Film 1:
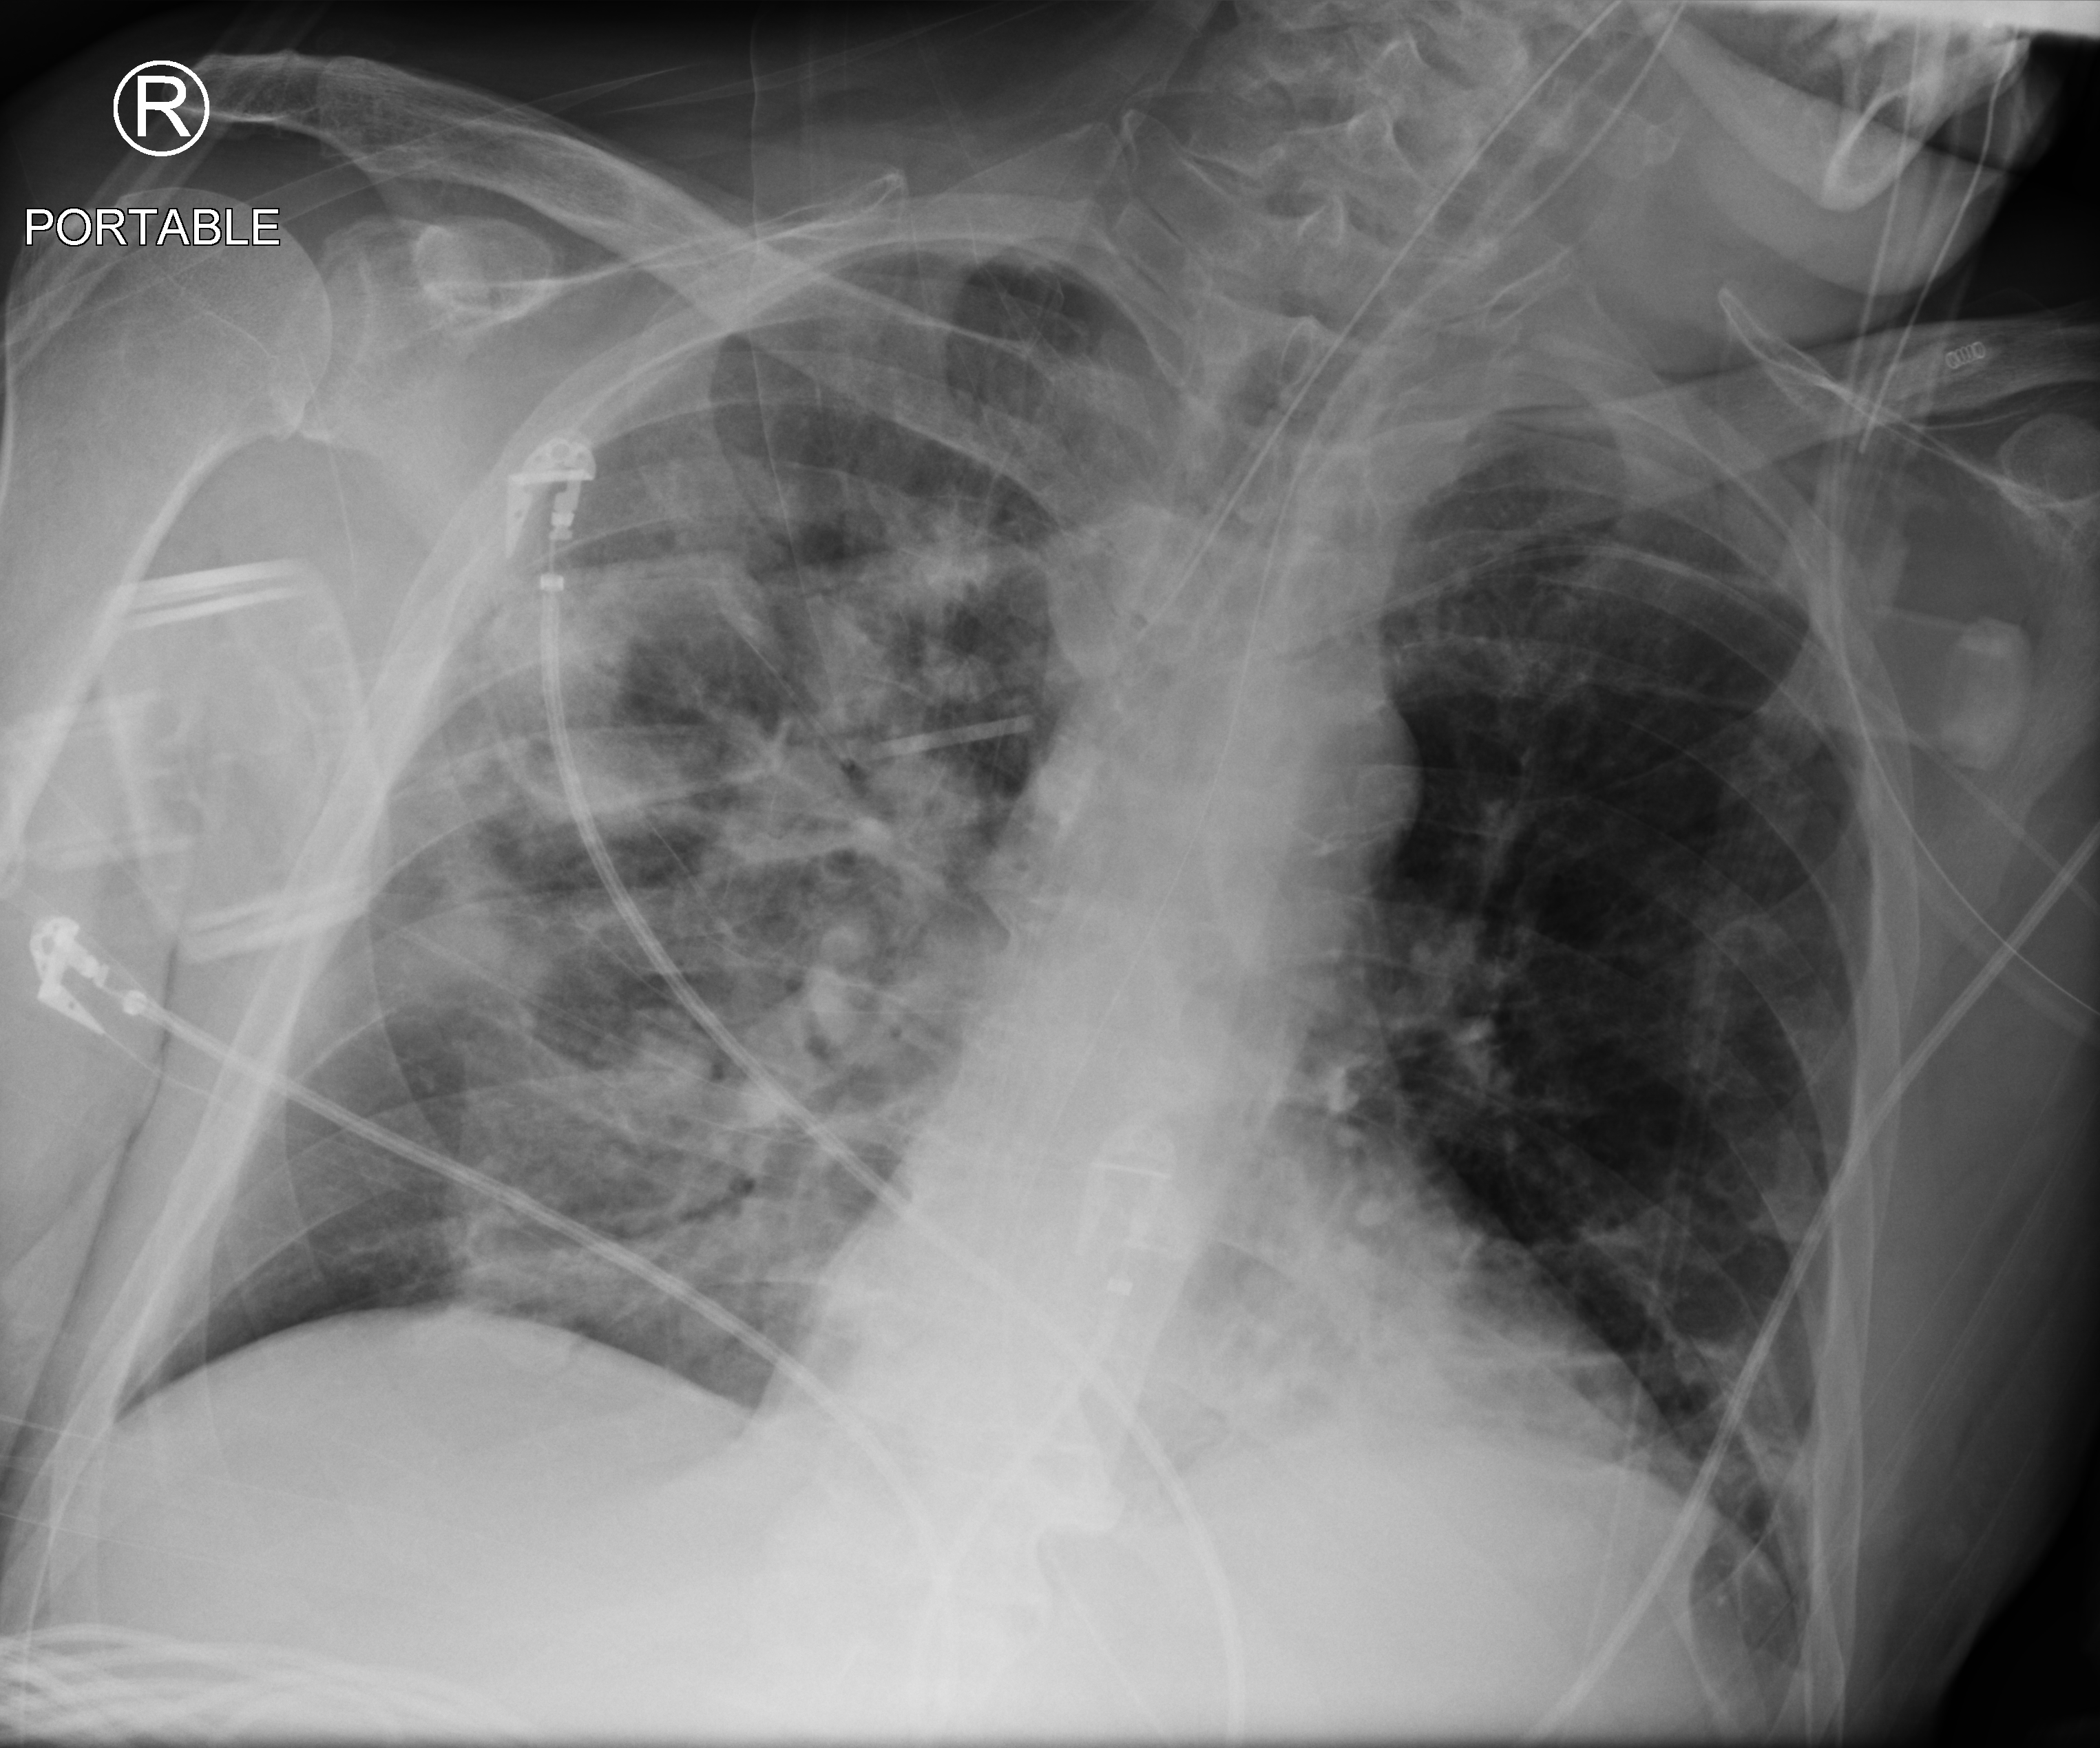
Frontal chest radiograph.
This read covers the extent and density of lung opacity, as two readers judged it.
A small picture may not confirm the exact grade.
Right lung: mixed opacity, mostly consolidation, involving over 75%. Left lung: mixed opacity, mostly ground-glass, involving 51–75%.
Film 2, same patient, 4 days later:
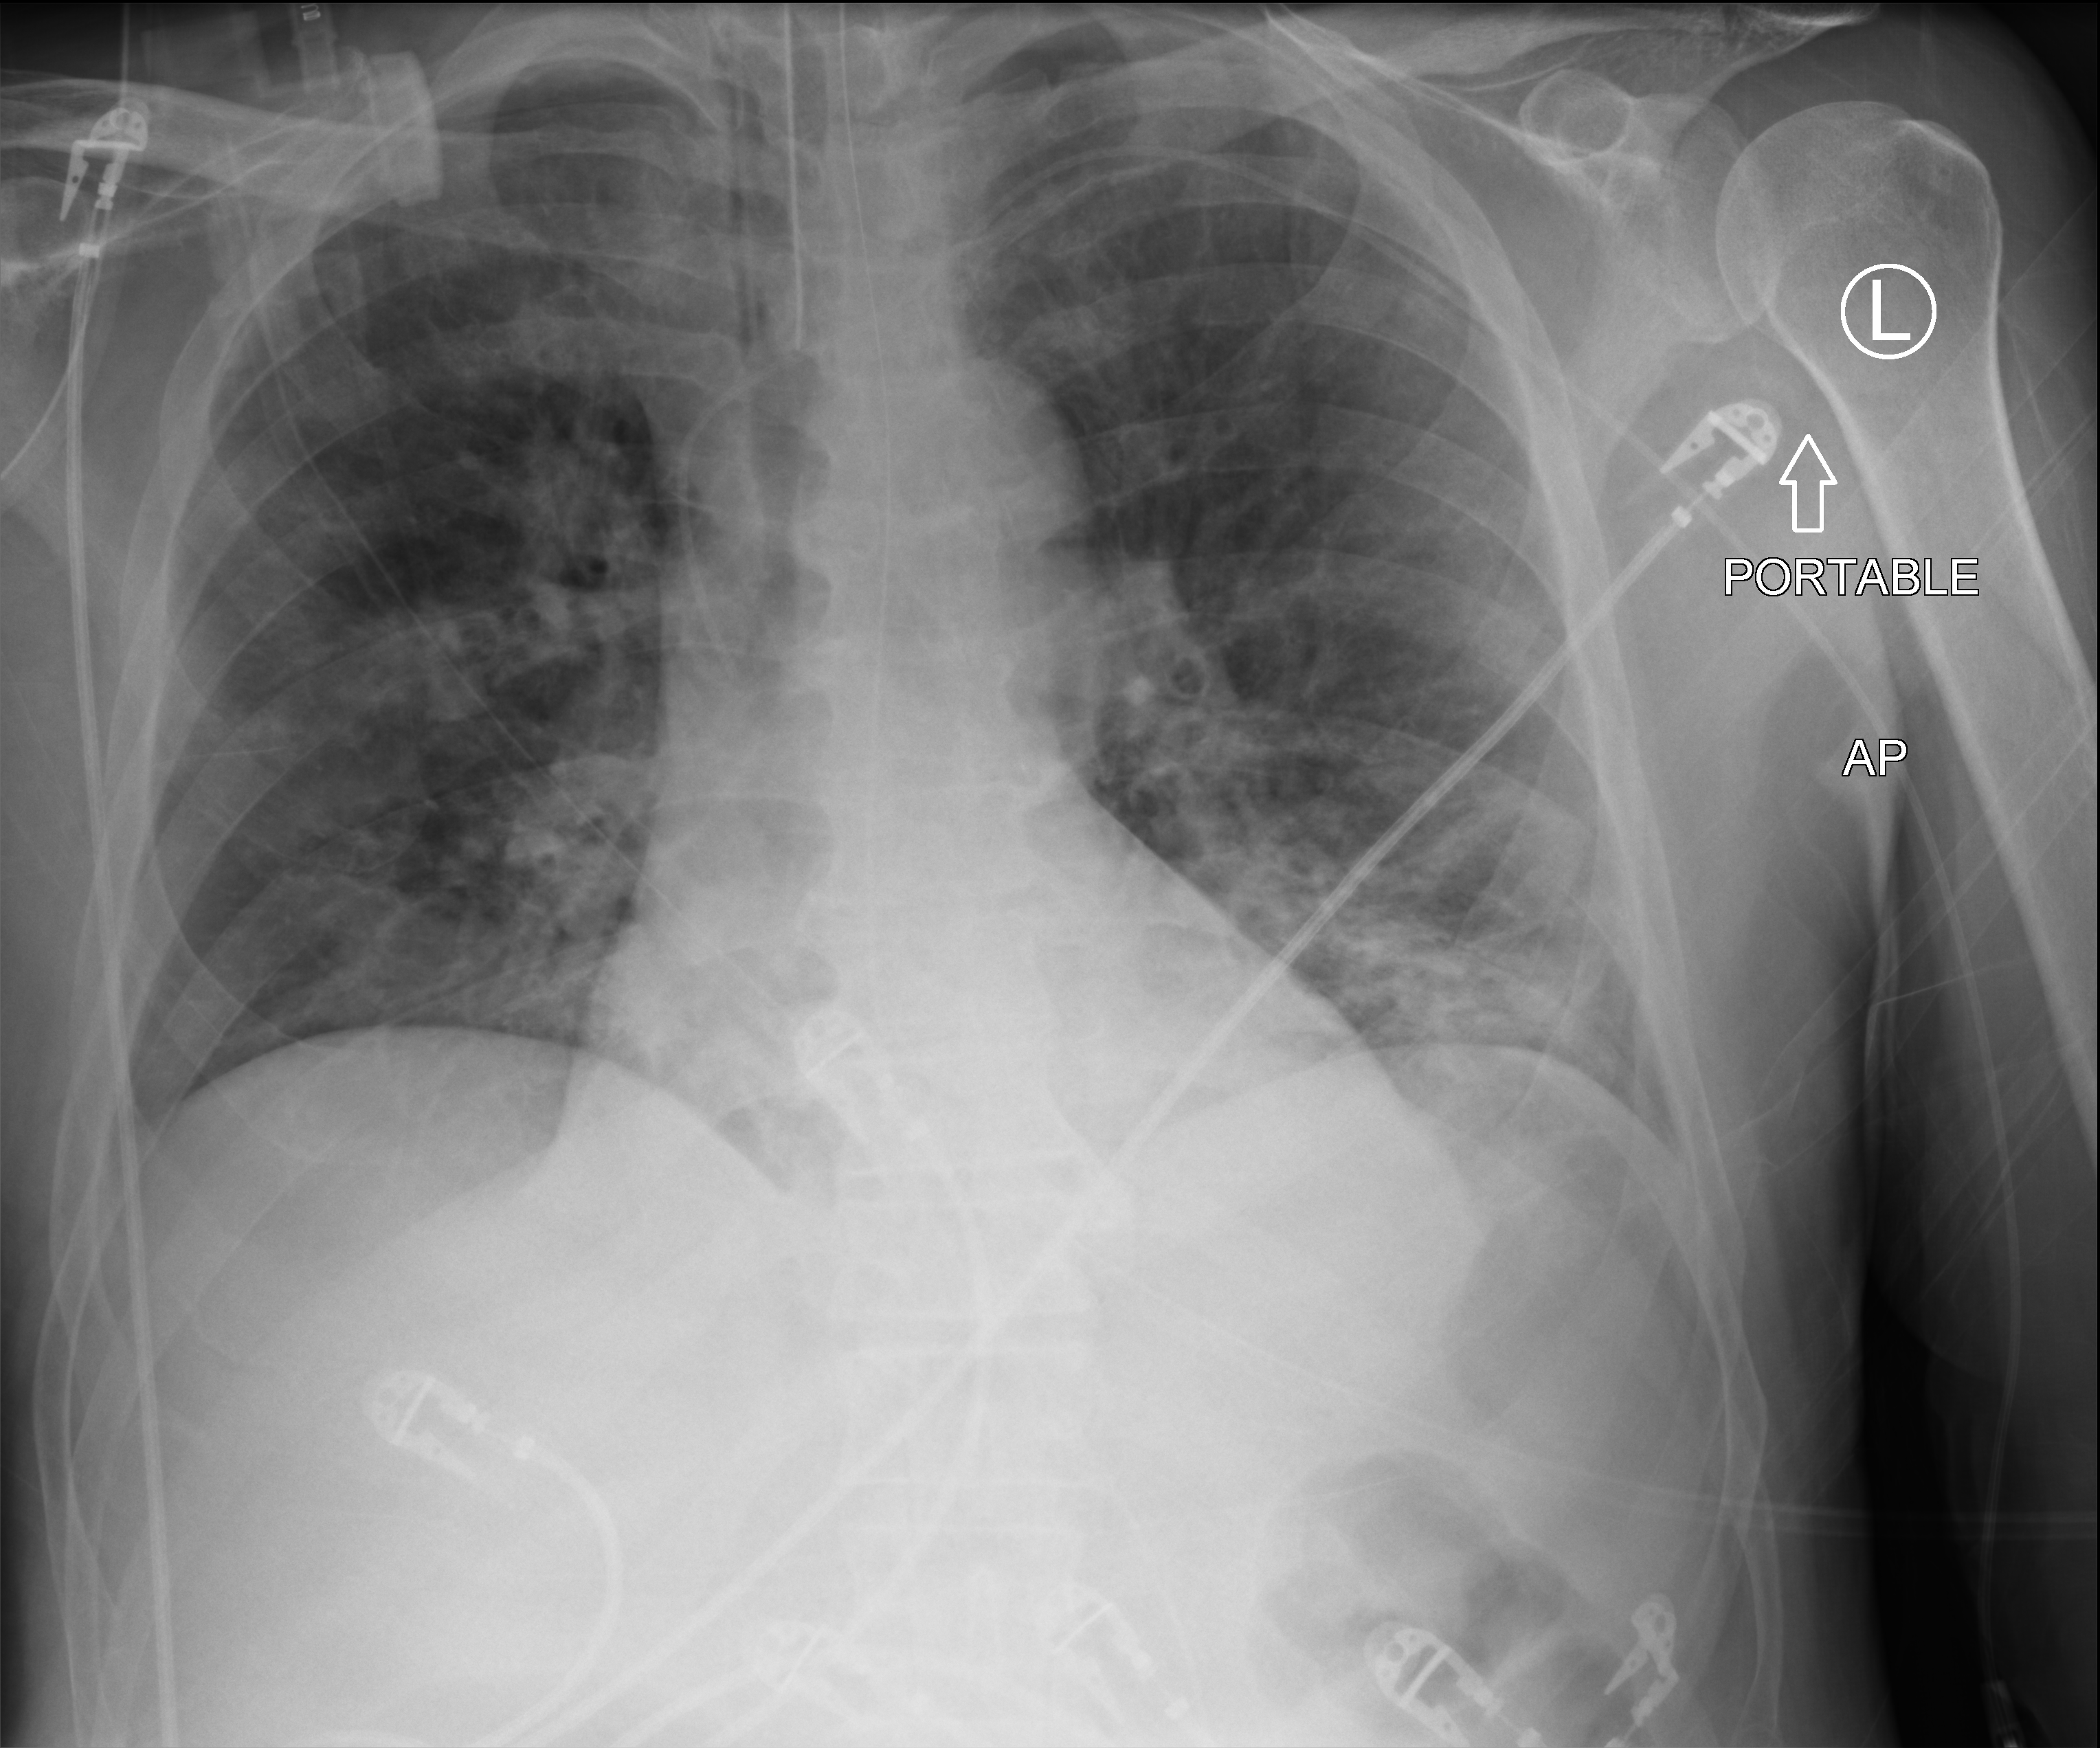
Right lung: mixed opacity, mostly ground-glass, involving over 75%. Left lung: mixed opacity, mostly ground-glass, involving 51–75%.
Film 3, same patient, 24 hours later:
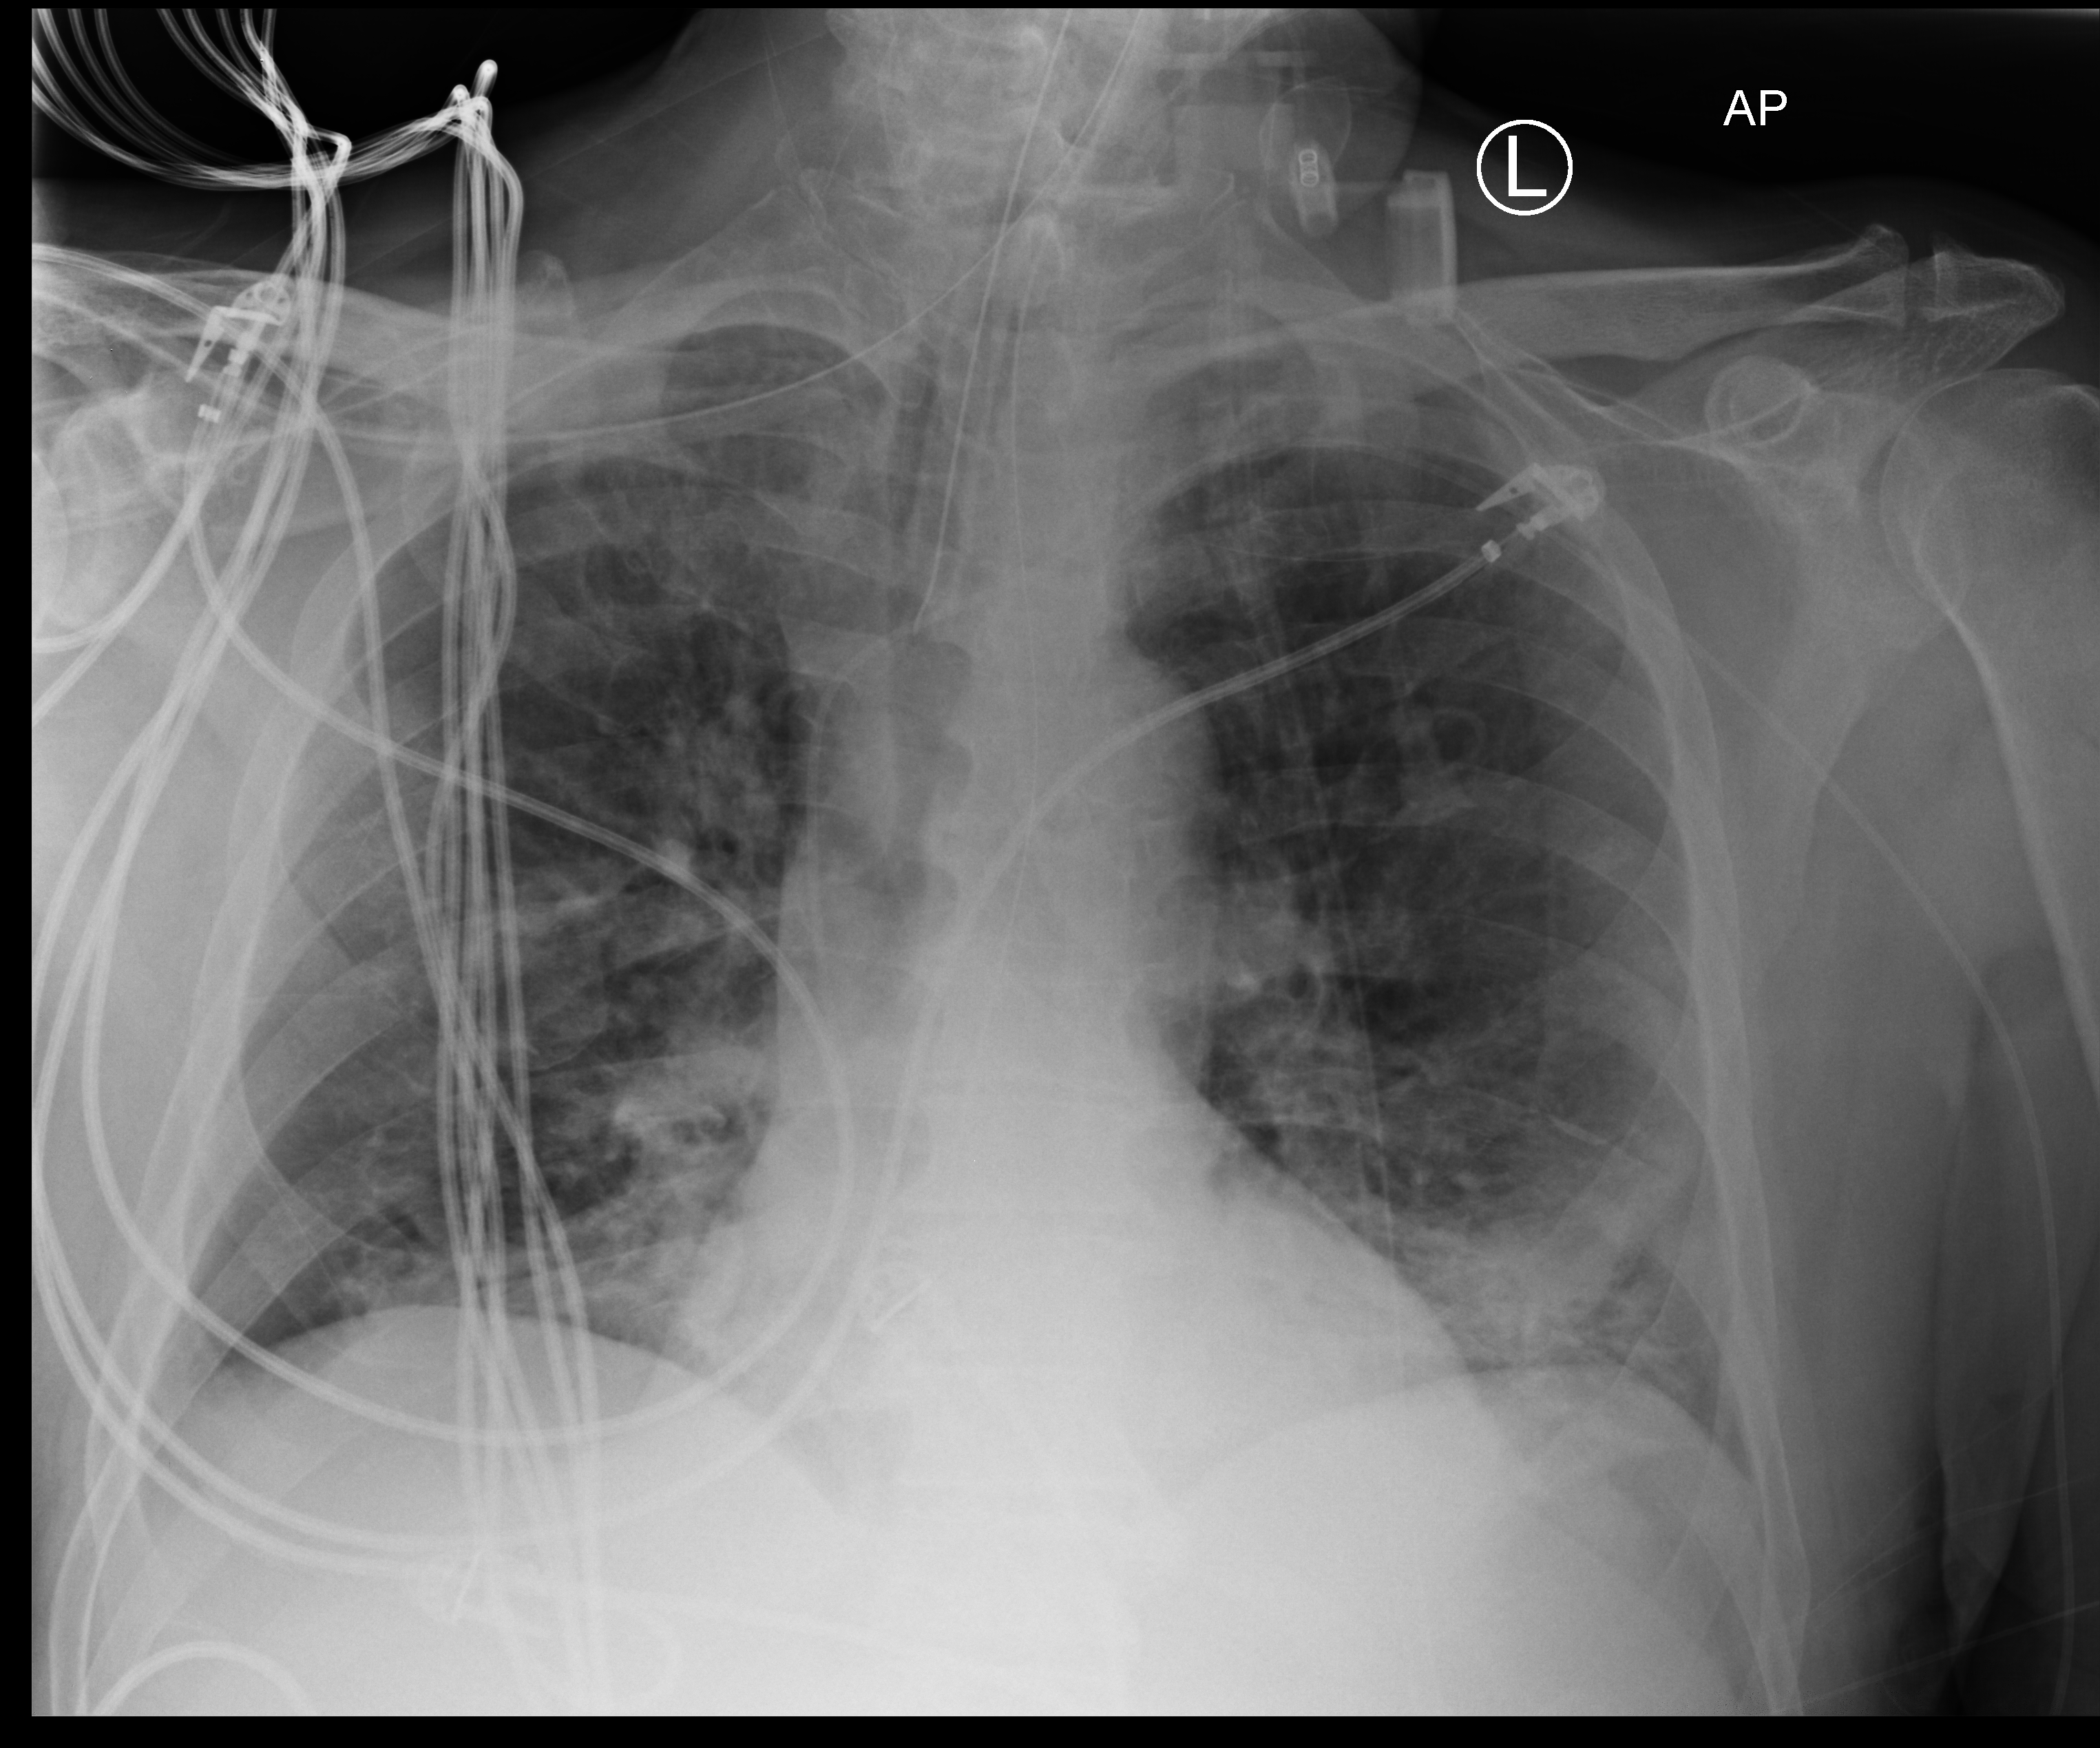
Right lung: mixed opacity, mostly ground-glass, involving 51–100% (readers differ). Left lung: mixed opacity, mostly ground-glass, involving 25–50%.
From the first film to the last, mean total extent fell from 7 to 5.5 of 8.